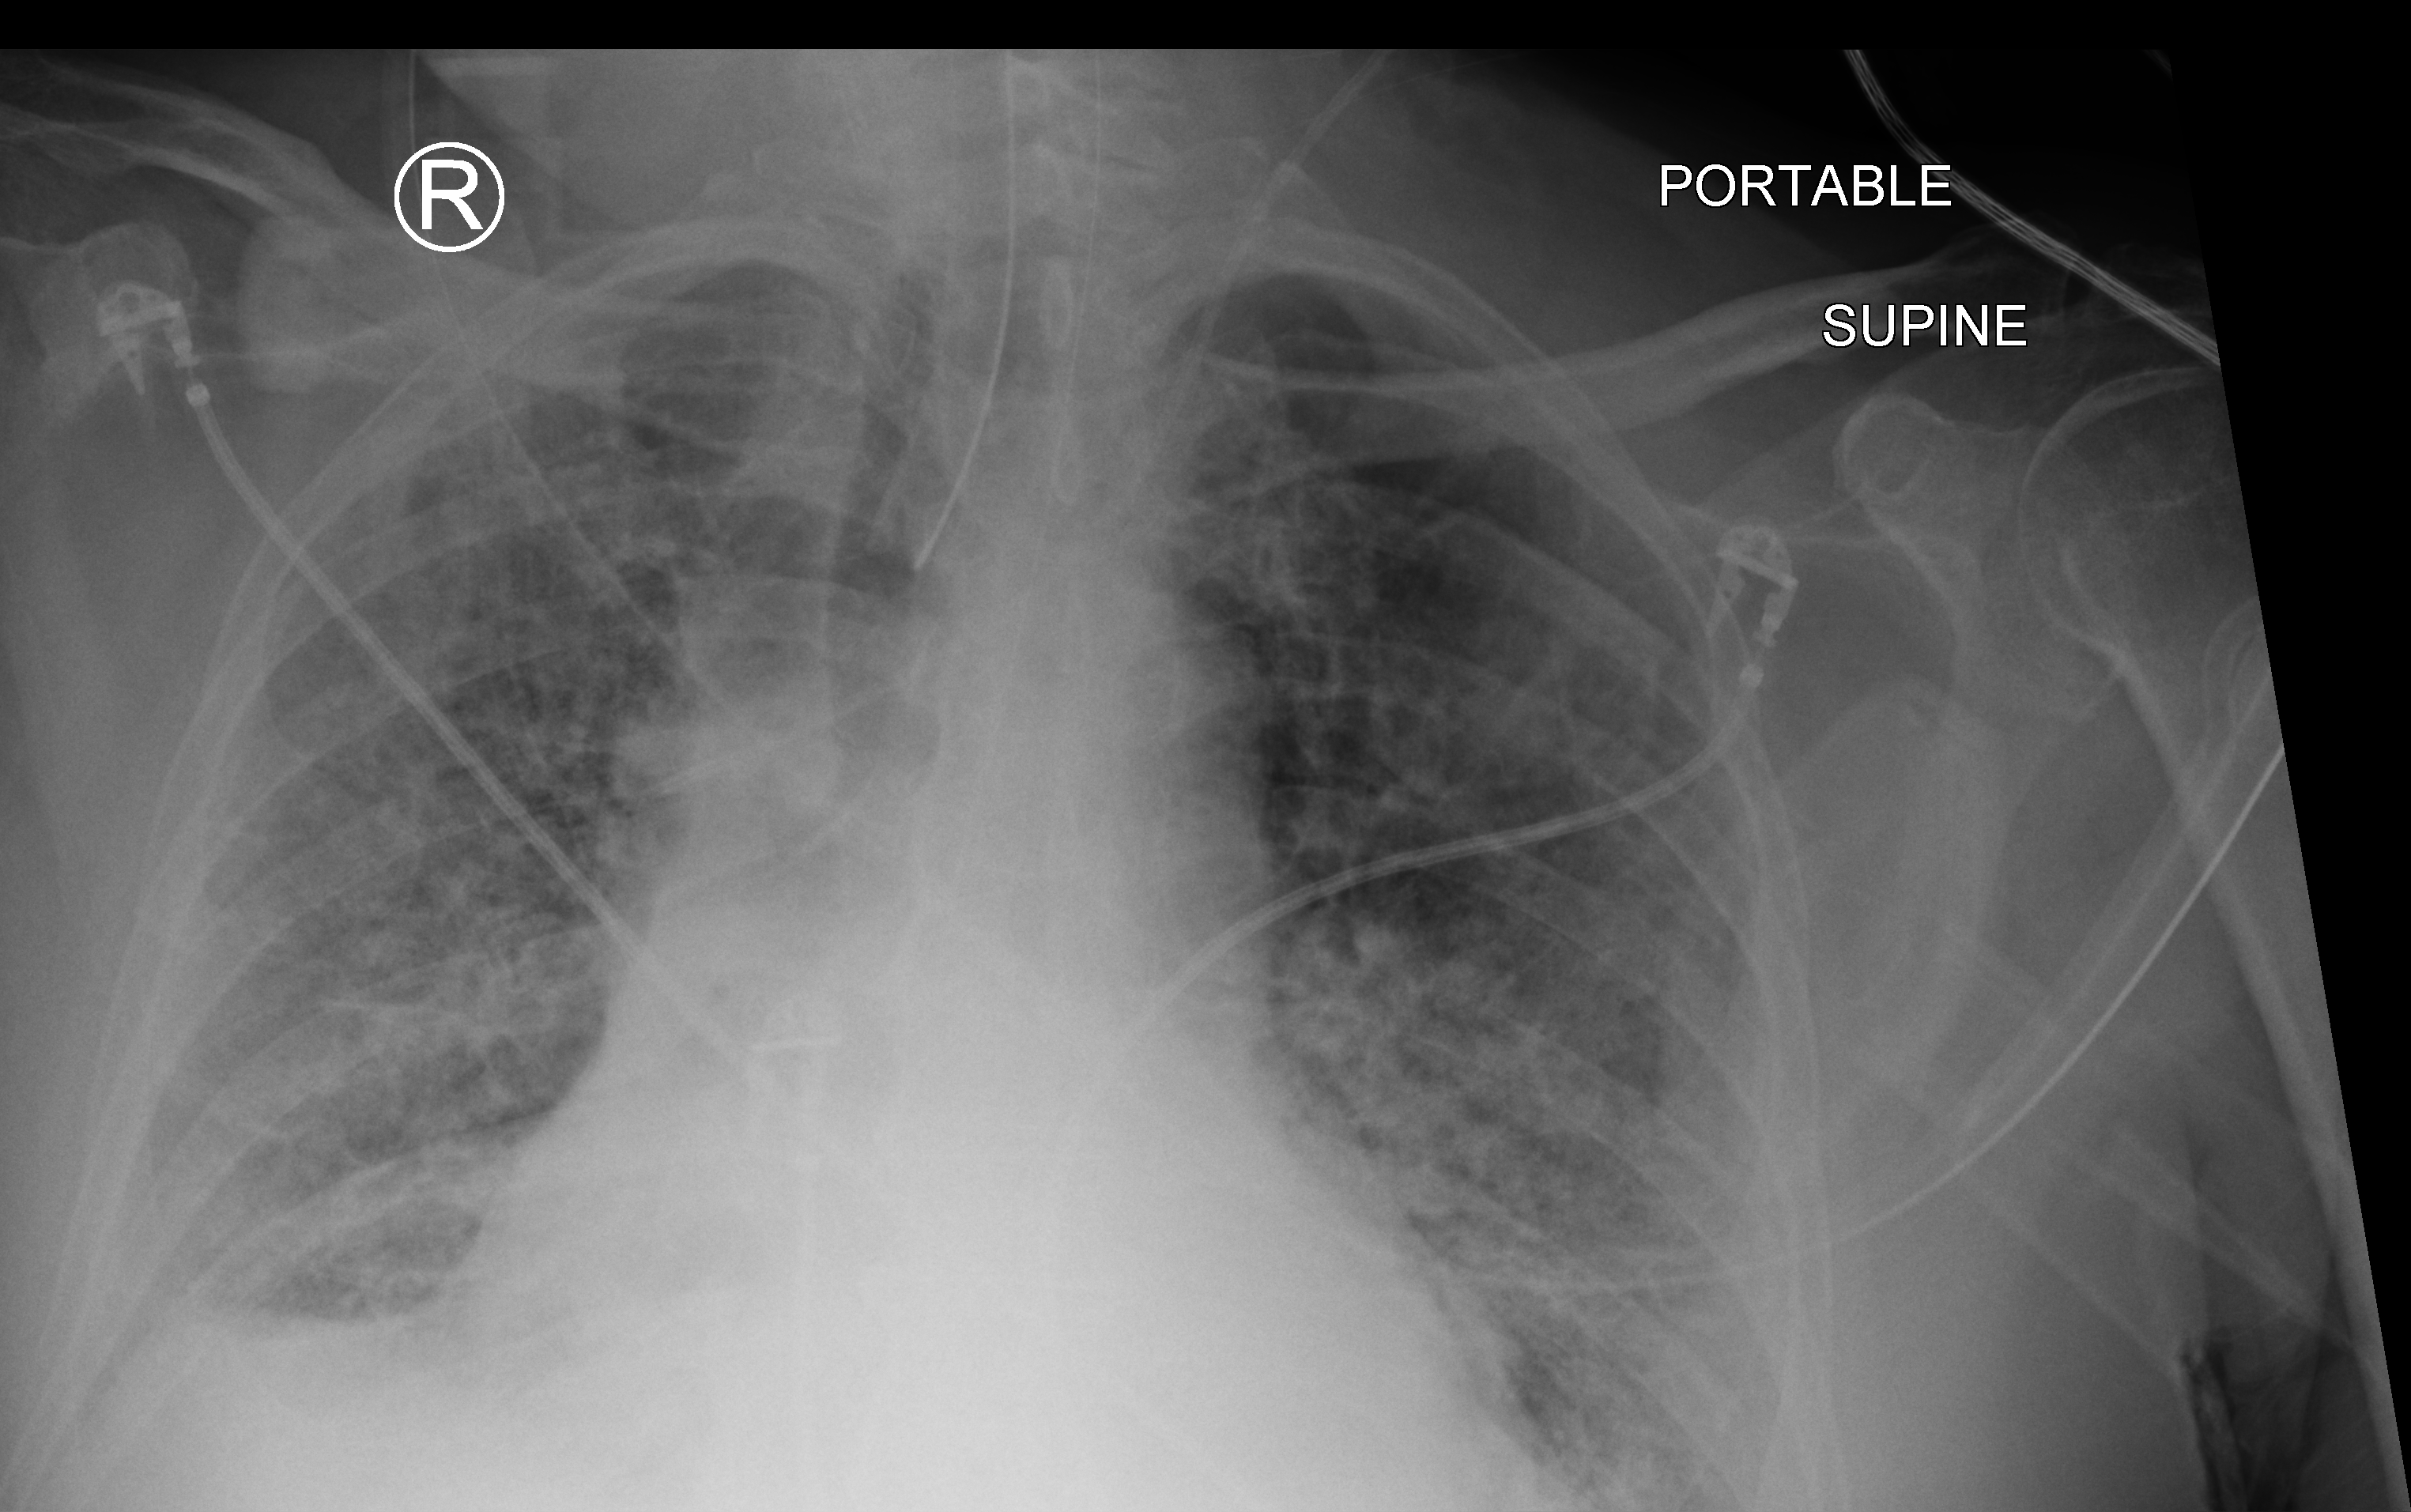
Frontal chest film.
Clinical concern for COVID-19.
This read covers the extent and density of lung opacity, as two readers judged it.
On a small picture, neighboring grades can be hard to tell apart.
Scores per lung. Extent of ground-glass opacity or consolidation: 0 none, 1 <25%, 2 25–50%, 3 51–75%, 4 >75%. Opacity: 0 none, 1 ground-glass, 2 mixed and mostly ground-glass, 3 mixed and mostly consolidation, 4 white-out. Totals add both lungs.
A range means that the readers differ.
Right lung extent 2–3, opacity 1; left lung extent 2–3, opacity 1. Mean totals: extent 5 of 8, opacity 2 of 8.